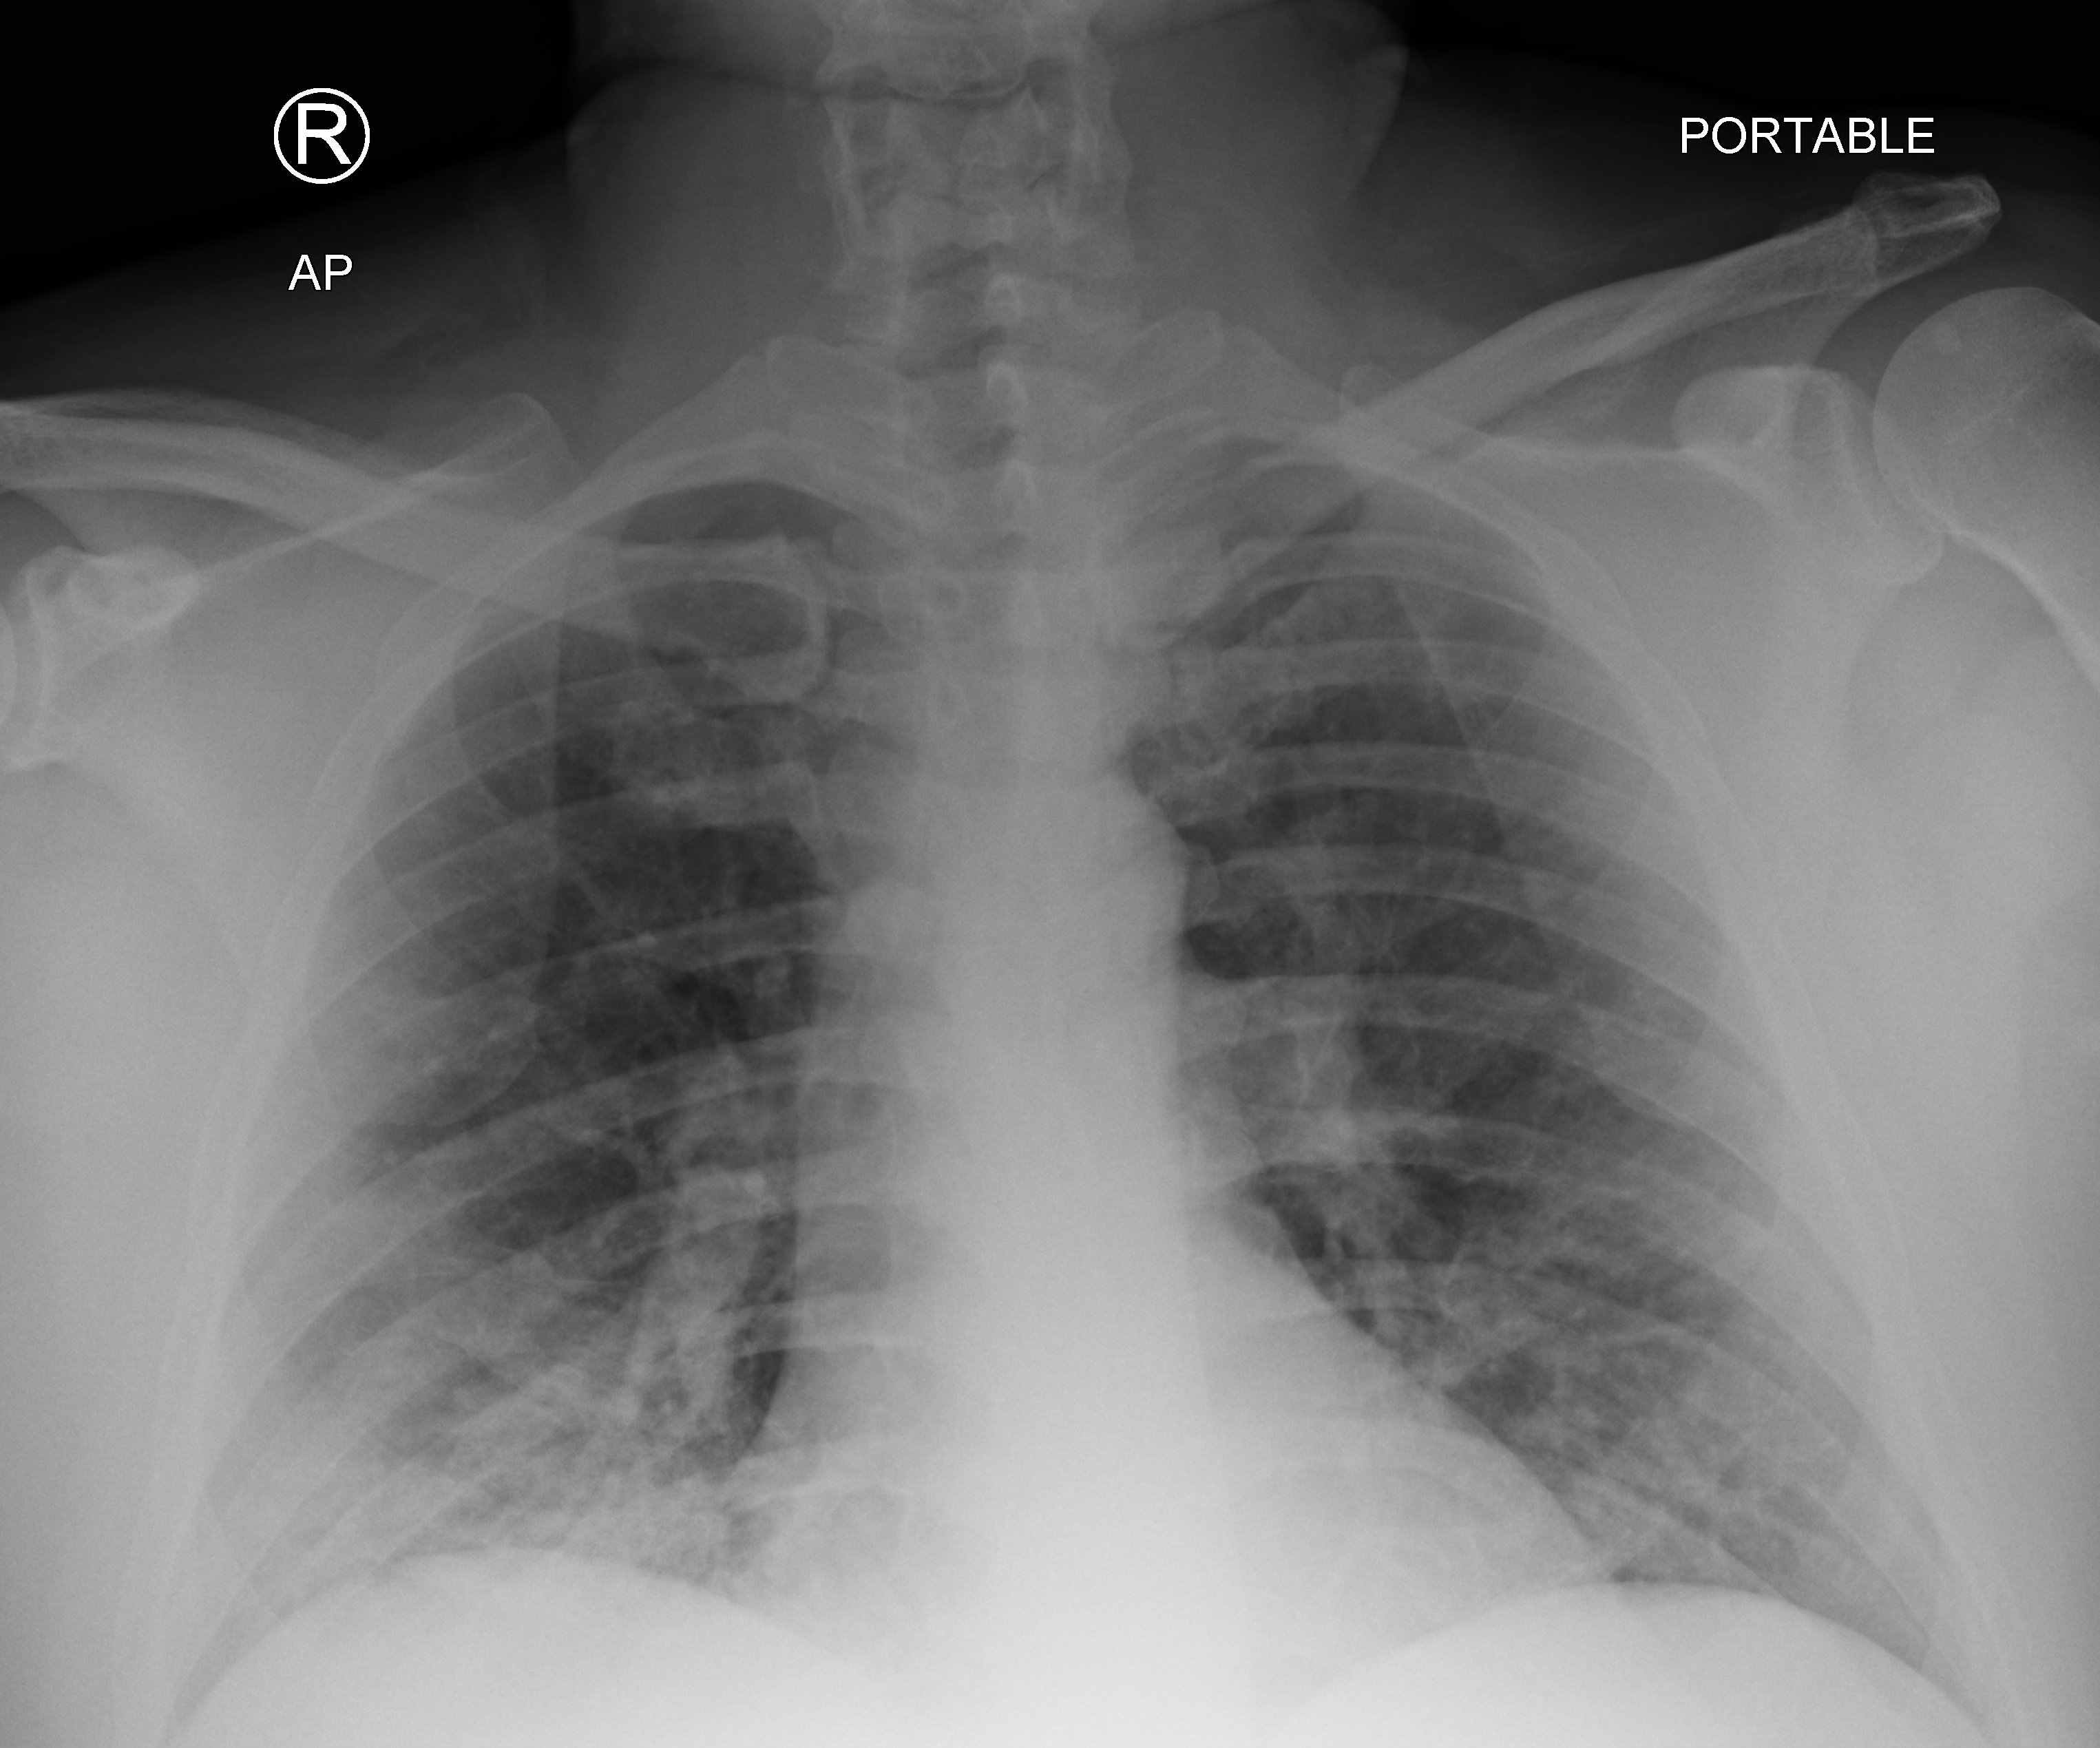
Frontal chest film.
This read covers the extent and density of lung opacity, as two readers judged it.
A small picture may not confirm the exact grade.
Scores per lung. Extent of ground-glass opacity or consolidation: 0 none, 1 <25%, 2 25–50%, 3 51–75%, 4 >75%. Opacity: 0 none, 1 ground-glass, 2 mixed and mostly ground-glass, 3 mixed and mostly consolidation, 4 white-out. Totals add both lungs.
Reader 1: extent right 2, left 2 (total 4); opacity right 3, left 2 (total 5).
Reader 2: extent right 1, left 1 (total 2); opacity right 3, left 1 (total 4).